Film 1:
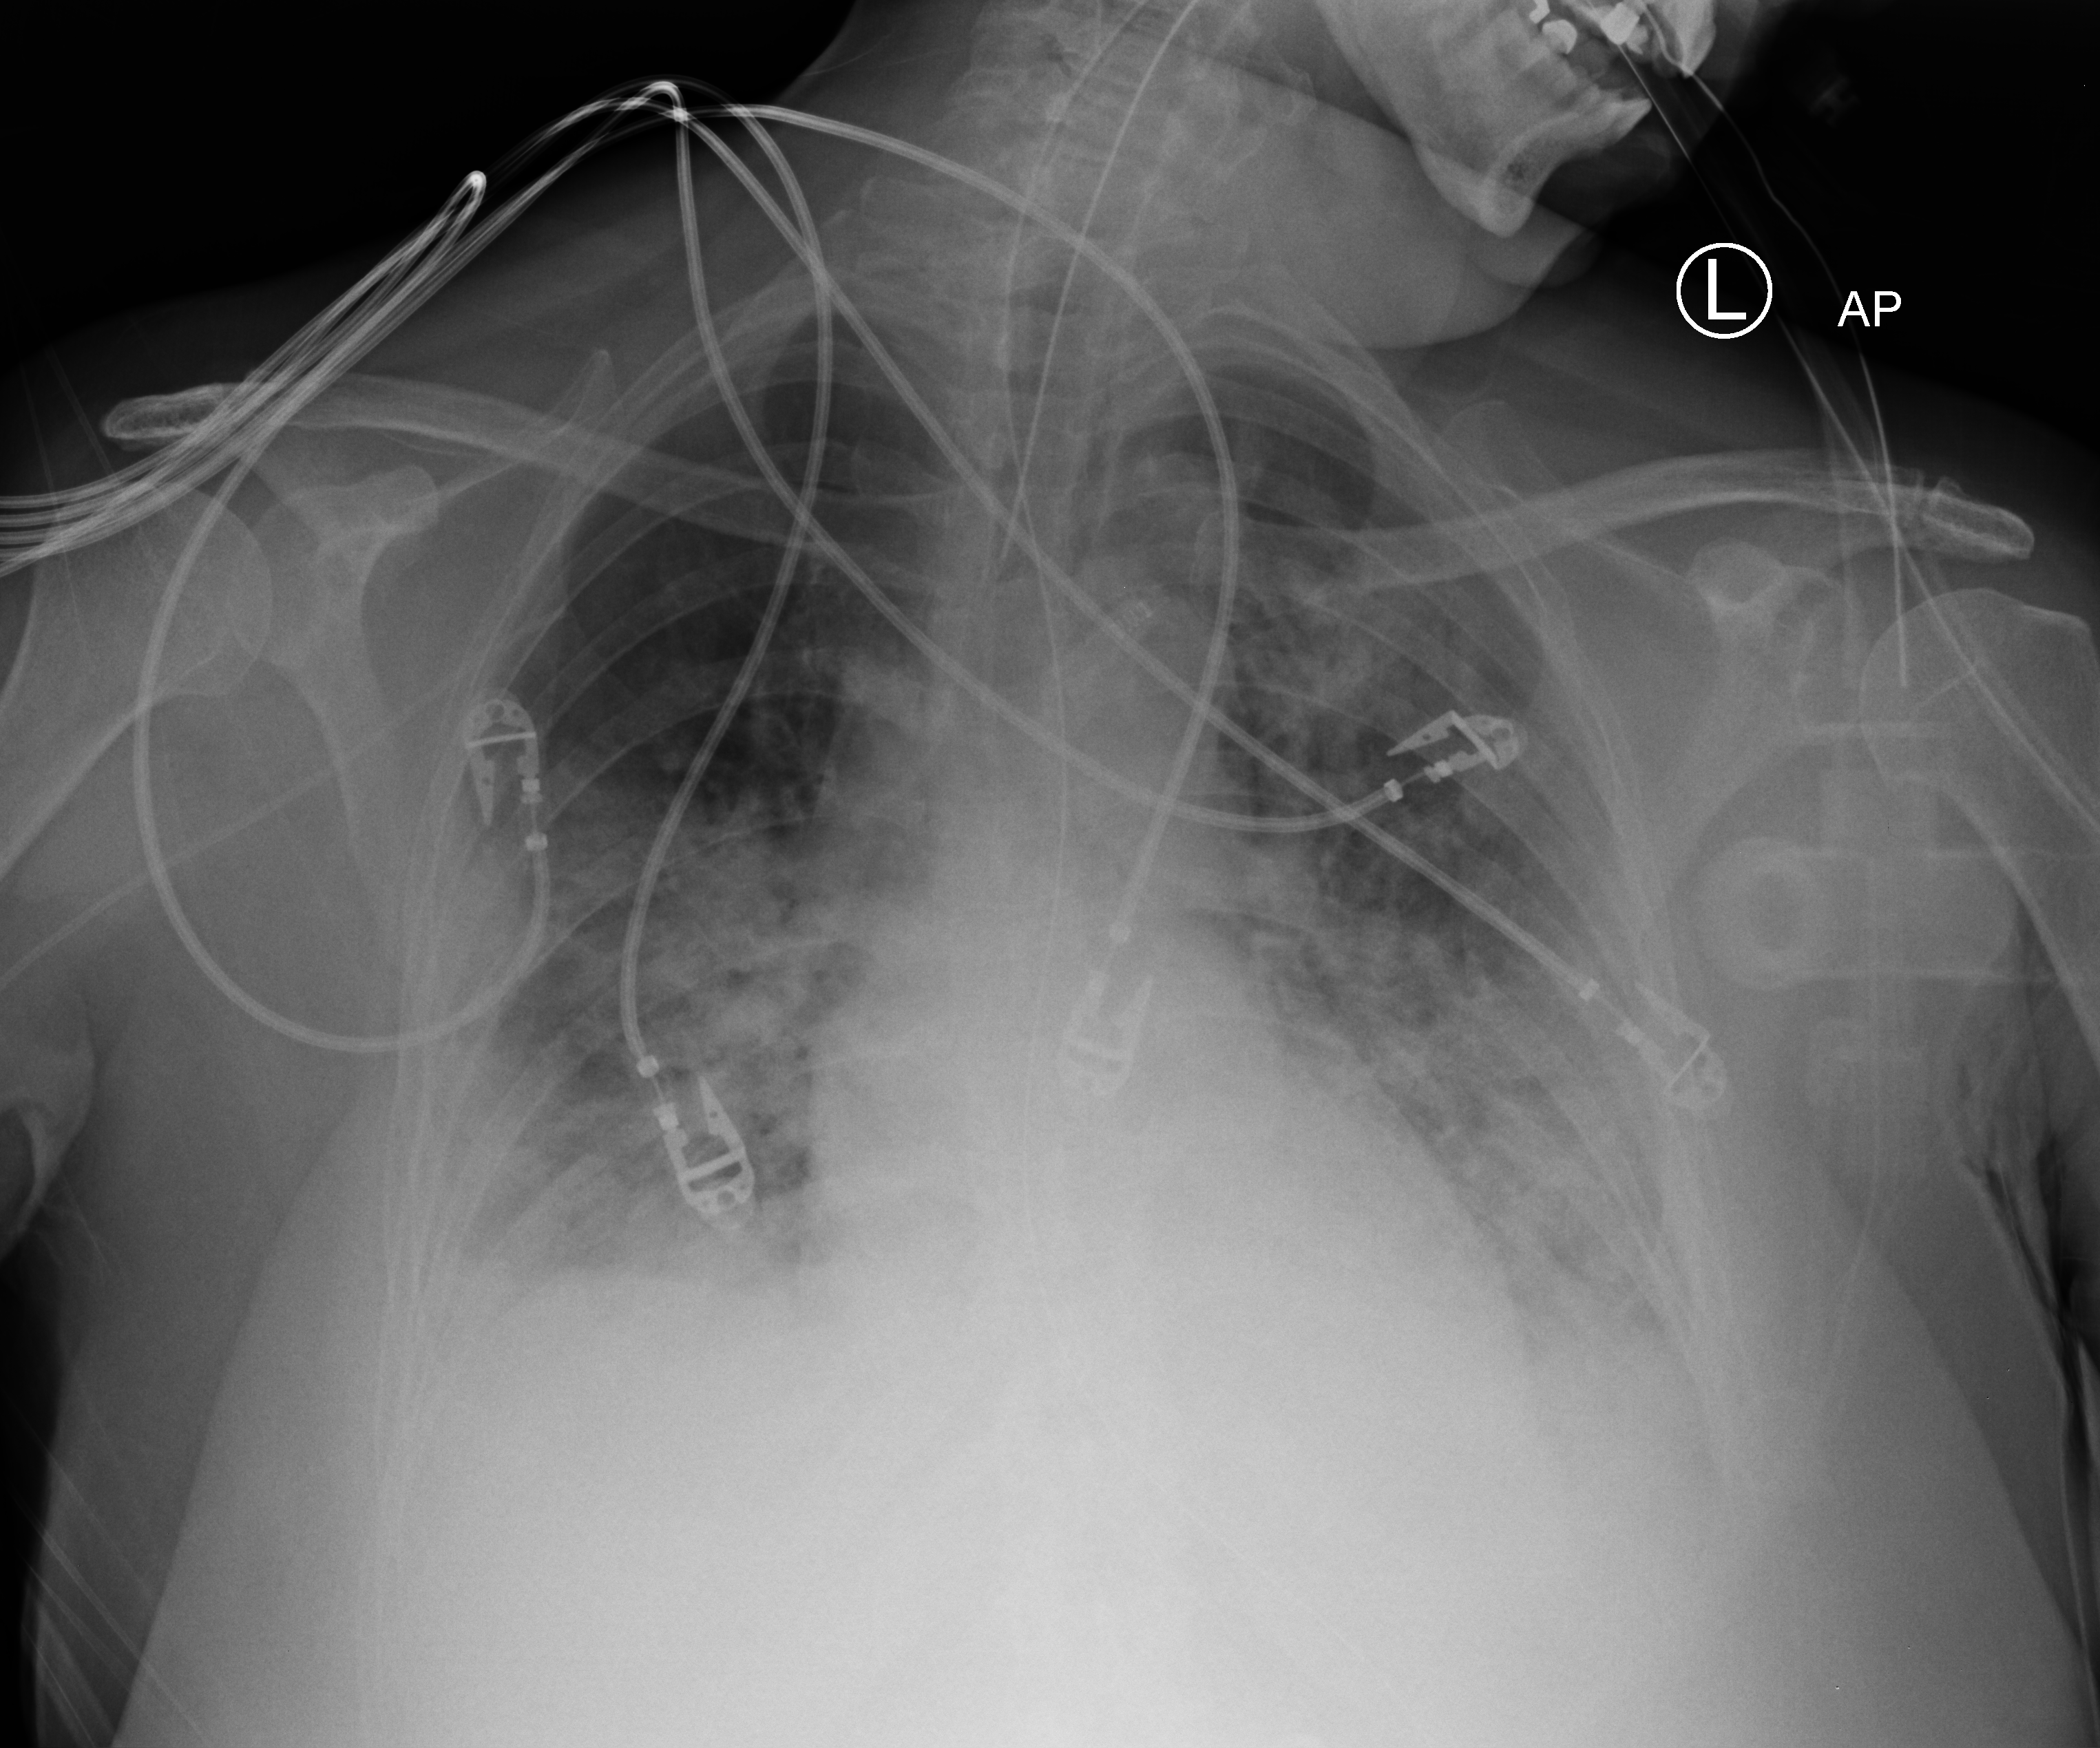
Chest X-ray, frontal view.
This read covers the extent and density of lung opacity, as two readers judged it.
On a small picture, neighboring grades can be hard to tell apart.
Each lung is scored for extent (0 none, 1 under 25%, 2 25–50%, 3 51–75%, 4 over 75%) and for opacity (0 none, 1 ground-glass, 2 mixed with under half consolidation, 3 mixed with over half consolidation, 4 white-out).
{"reads": [{"right_extent": 3, "right_opacity": 3, "left_extent": 4, "left_opacity": 3}, {"right_extent": 3, "right_opacity": 3, "left_extent": 4, "left_opacity": 3}]}
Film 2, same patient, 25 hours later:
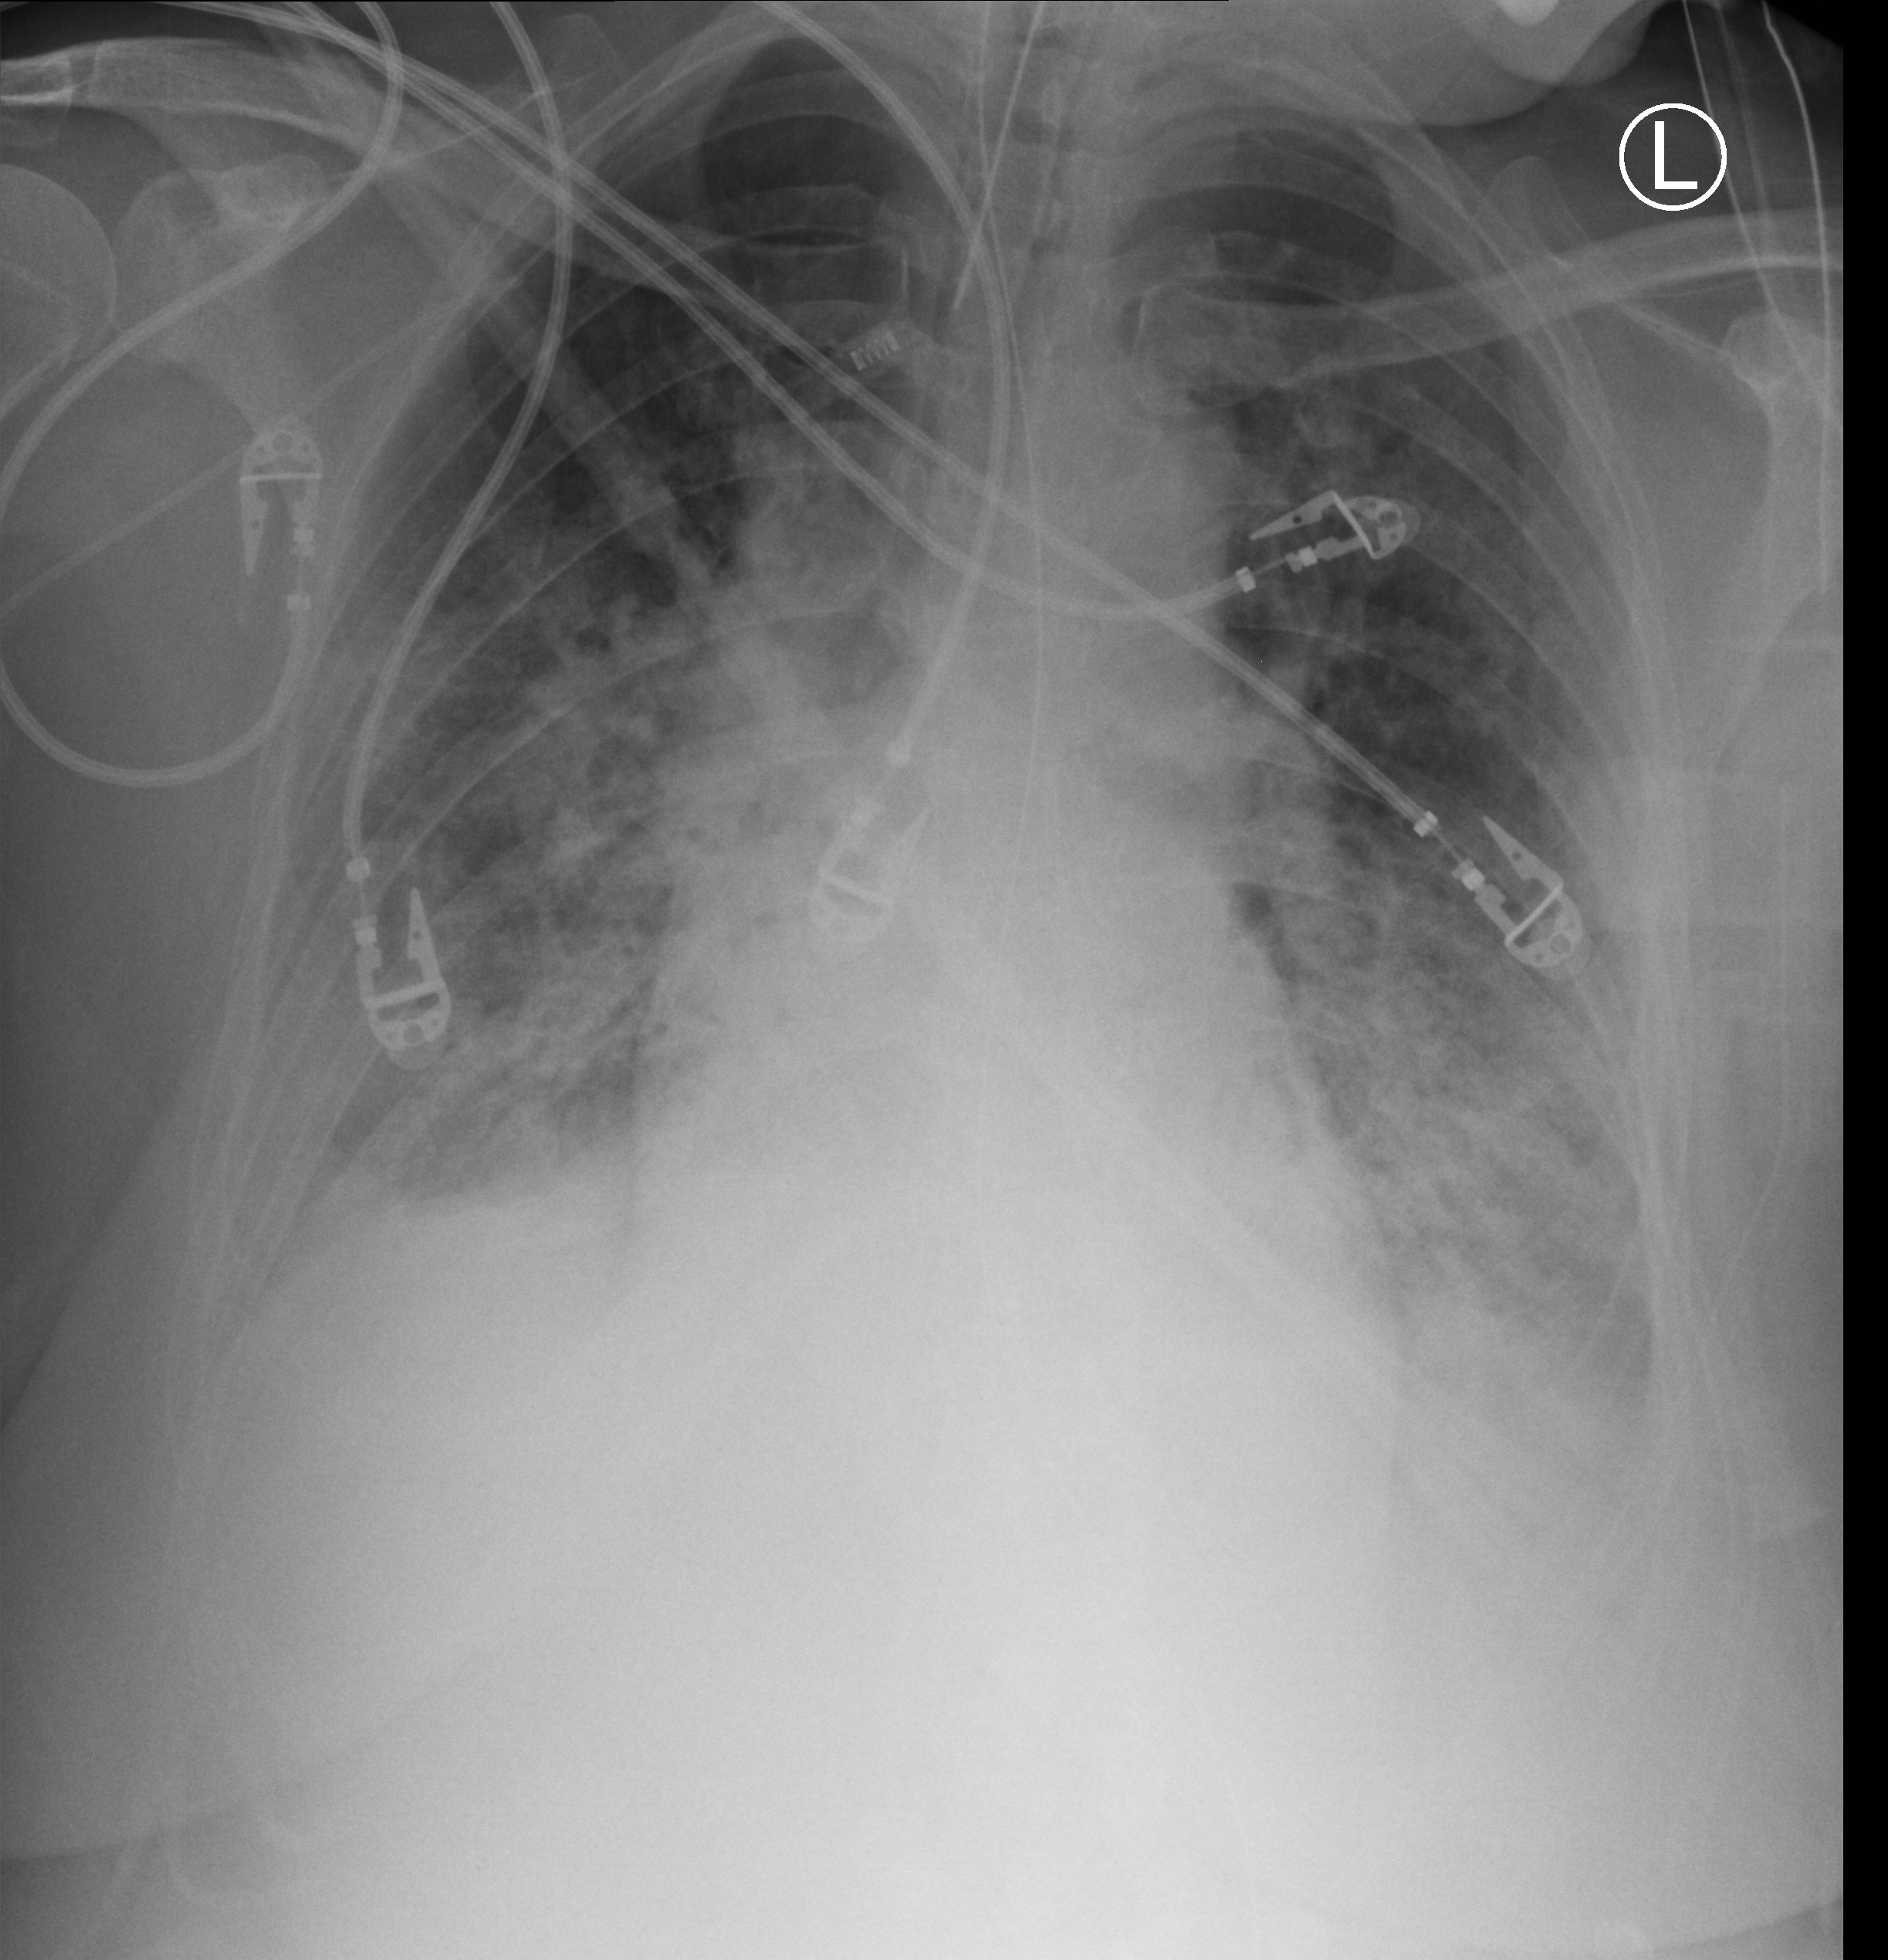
{"reads": [{"right_extent": 3, "right_opacity": 3, "left_extent": 3, "left_opacity": 3}, {"right_extent": 3, "right_opacity": 3, "left_extent": 4, "left_opacity": 3}]}
From the first film to the last, mean total extent fell from 7 to 6.5 of 8.